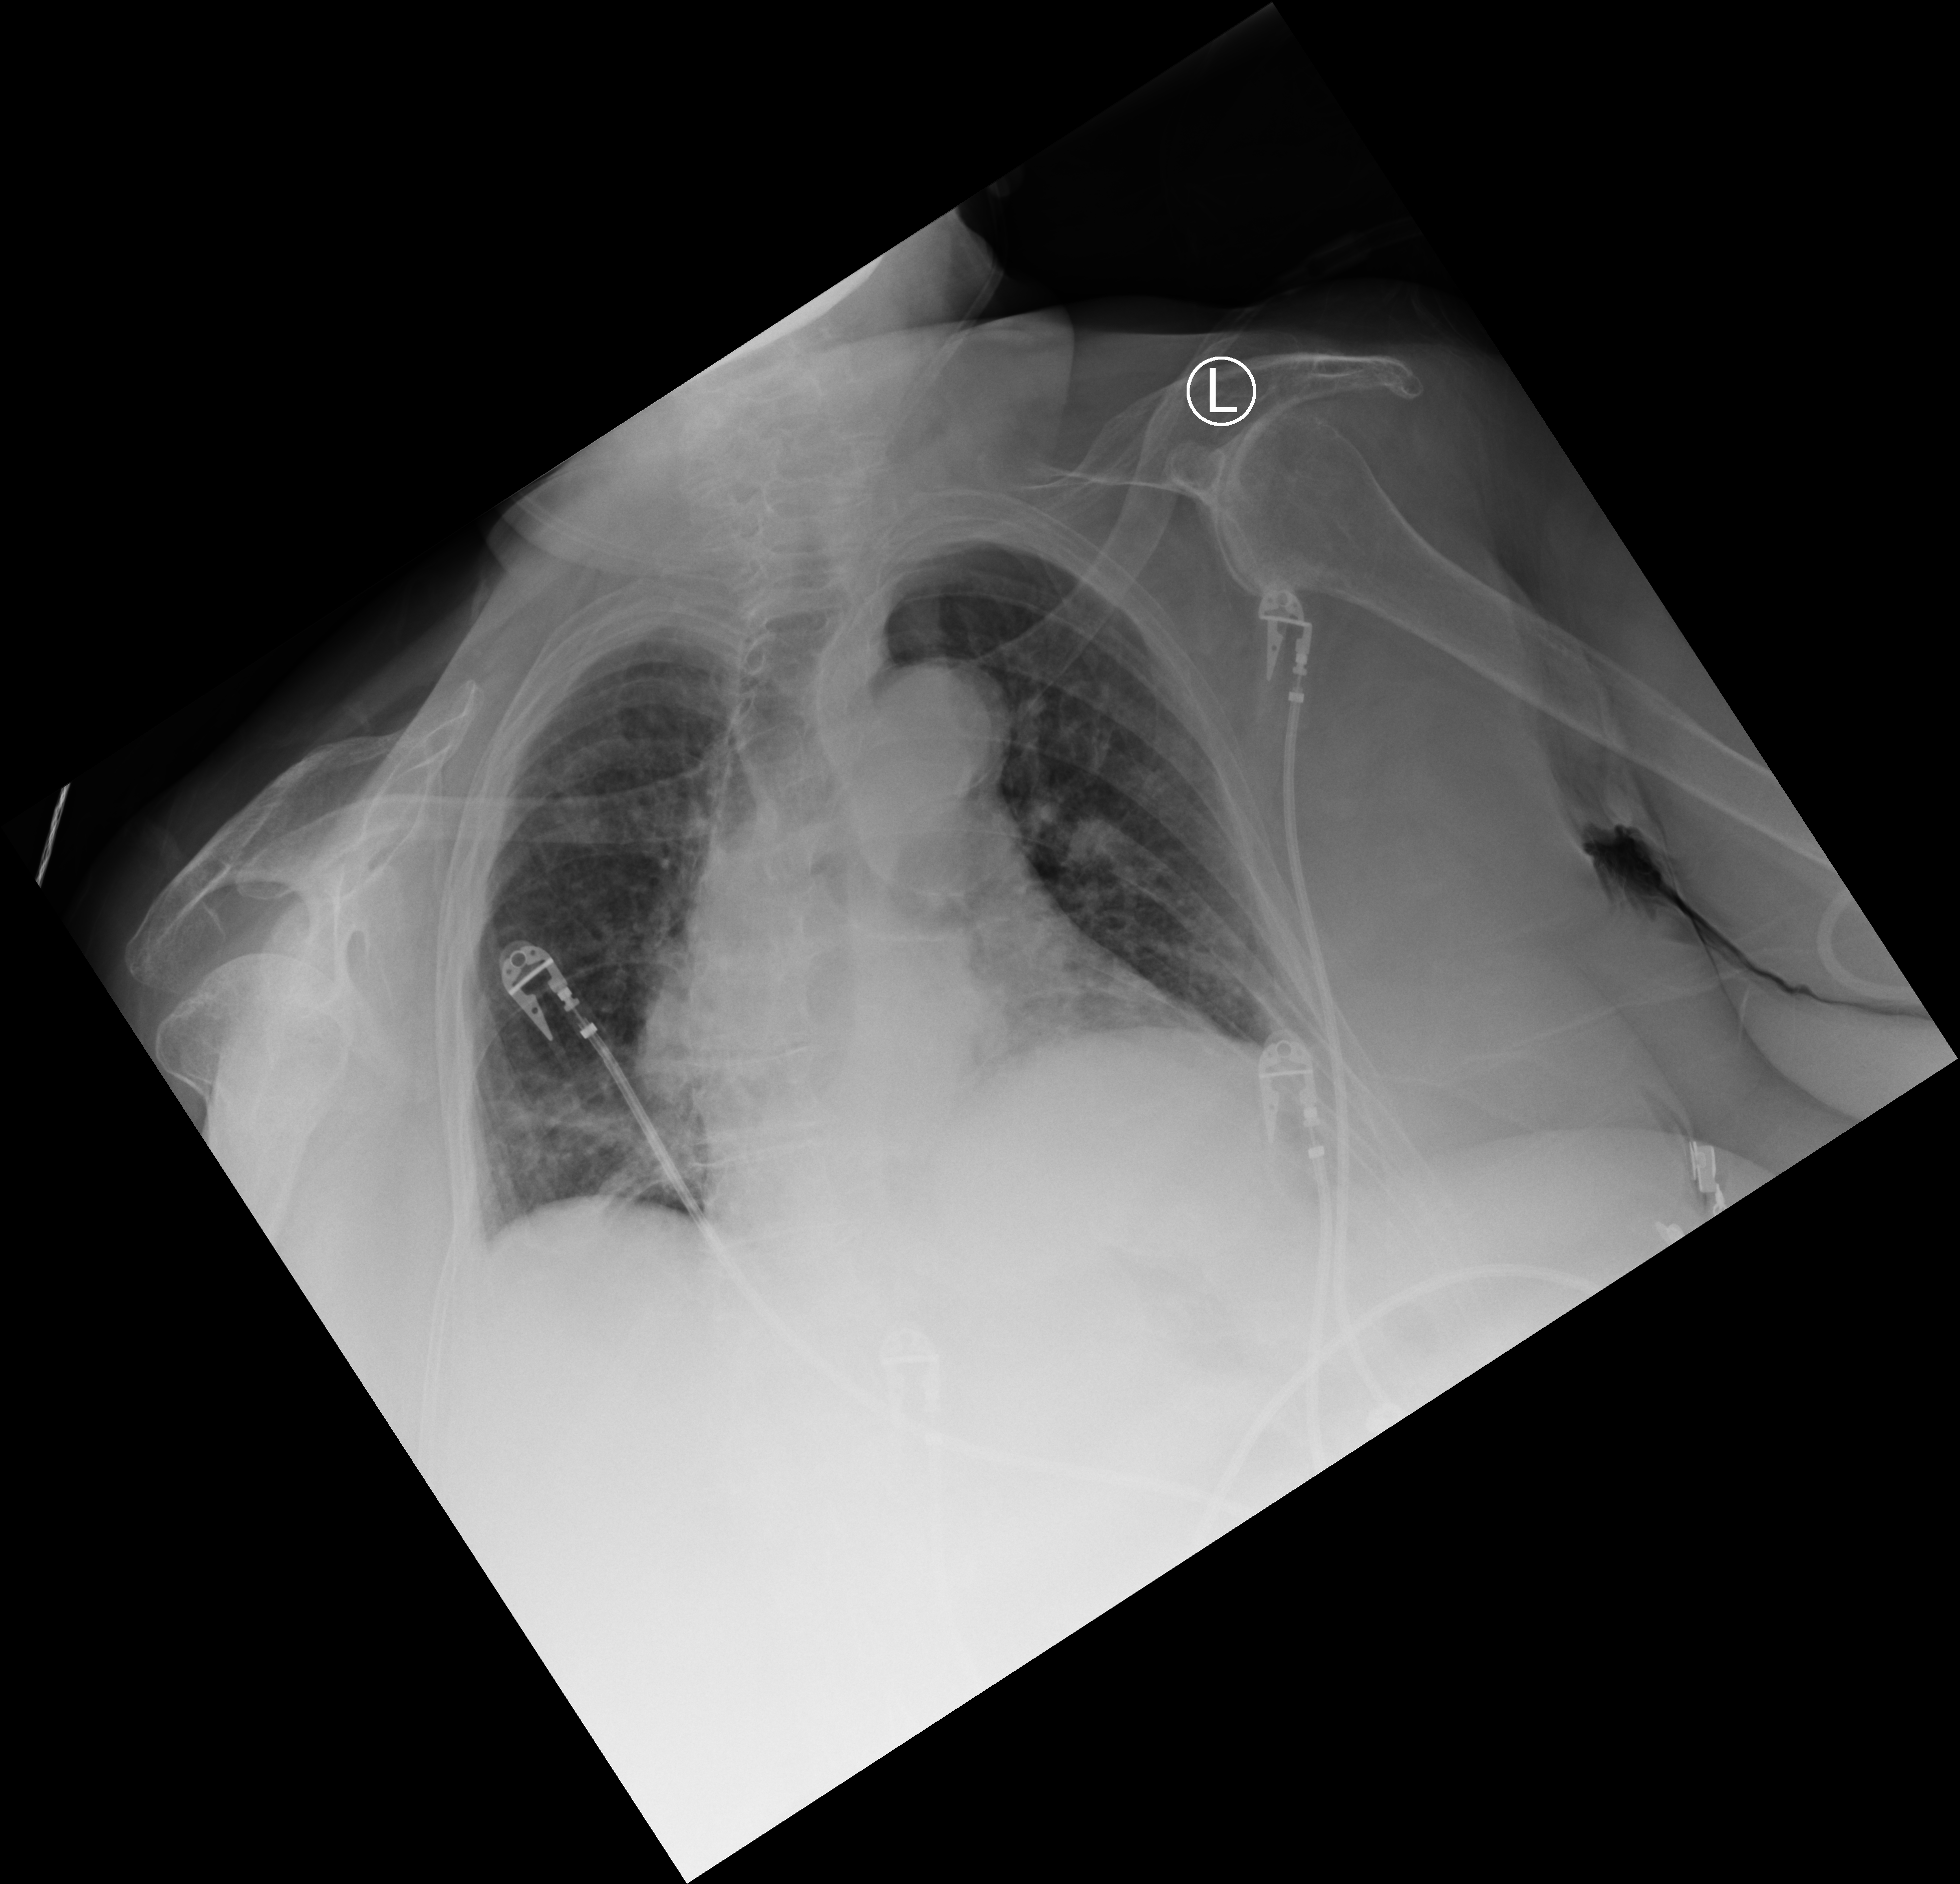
Frontal chest radiograph.
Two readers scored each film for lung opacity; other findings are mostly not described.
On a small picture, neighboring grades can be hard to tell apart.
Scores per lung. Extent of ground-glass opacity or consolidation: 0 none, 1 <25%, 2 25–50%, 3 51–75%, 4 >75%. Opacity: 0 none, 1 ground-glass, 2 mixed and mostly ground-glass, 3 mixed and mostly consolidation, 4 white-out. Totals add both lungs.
Reader 1: extent right 1, left 1 (total 2); opacity right 1, left 1 (total 2).
Reader 2: extent right 1, left 2 (total 3); opacity right 1, left 2 (total 3).